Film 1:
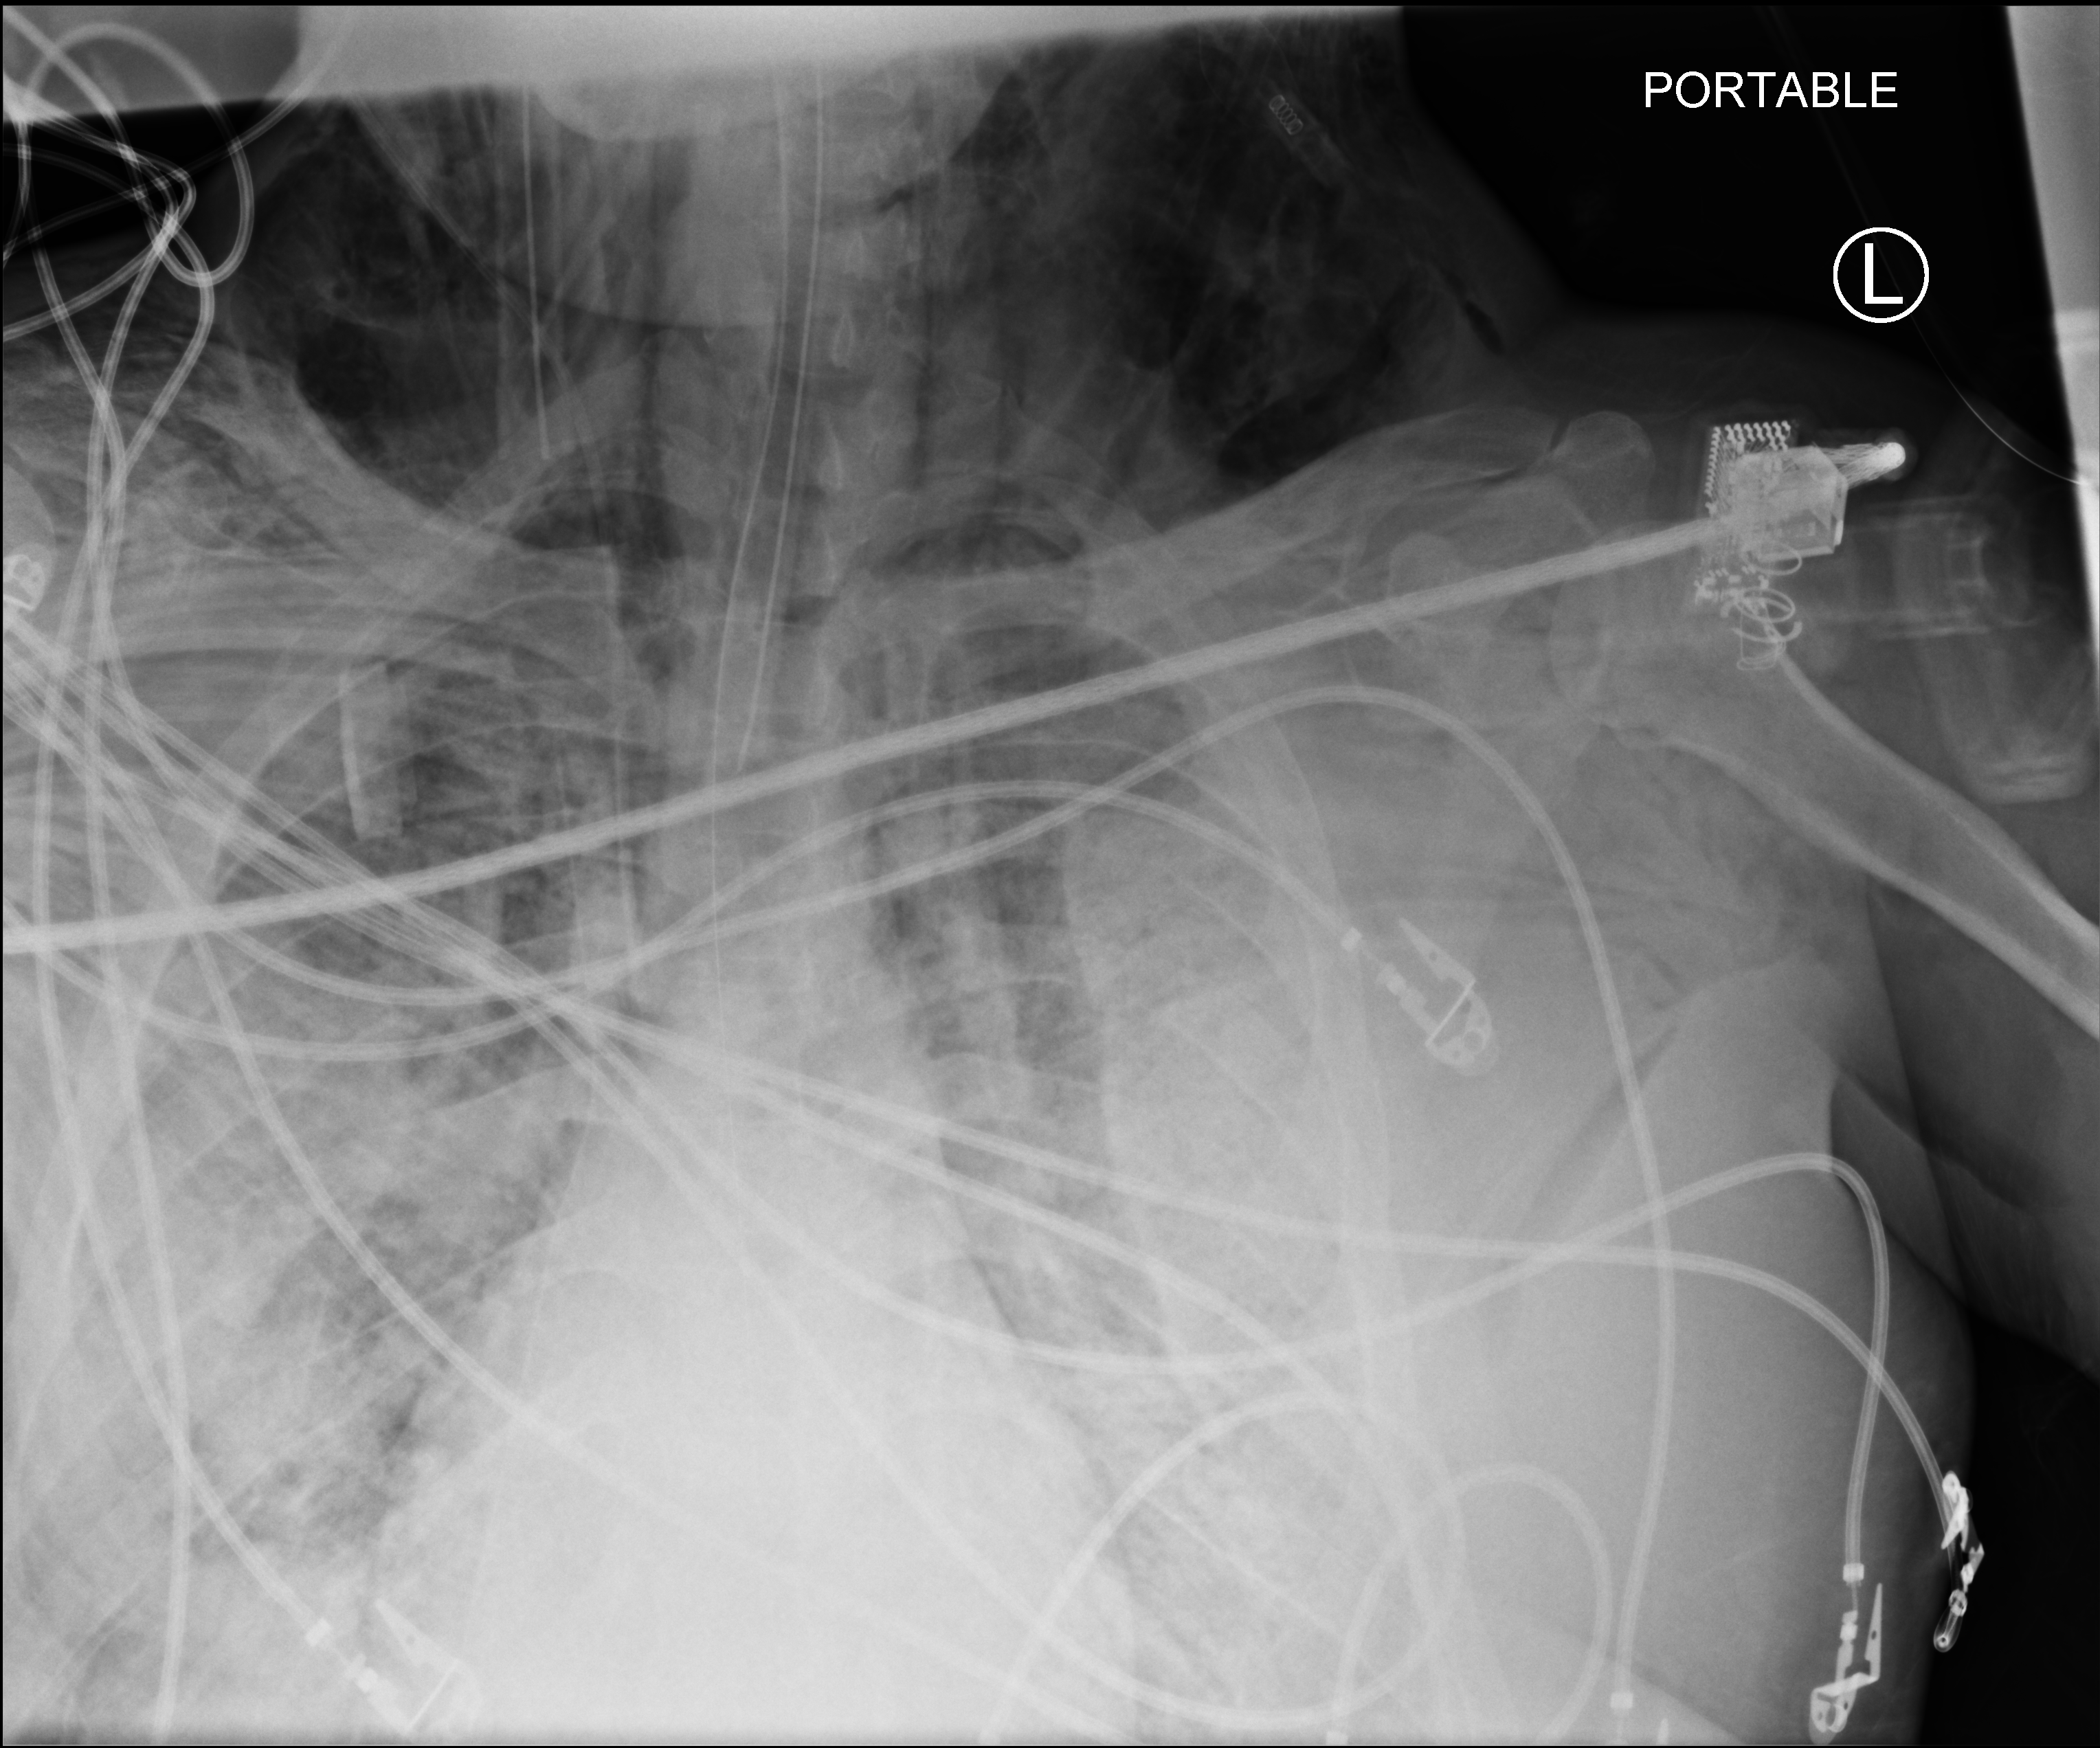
Chest X-ray, frontal view.
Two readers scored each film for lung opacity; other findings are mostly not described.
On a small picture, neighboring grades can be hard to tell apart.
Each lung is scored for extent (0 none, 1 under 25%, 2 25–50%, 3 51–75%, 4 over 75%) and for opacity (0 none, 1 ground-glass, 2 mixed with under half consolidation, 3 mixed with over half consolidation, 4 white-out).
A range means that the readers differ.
Right lung extent 4, opacity 3; left lung extent 4, opacity 3. Mean totals: extent 8 of 8, opacity 6 of 8.
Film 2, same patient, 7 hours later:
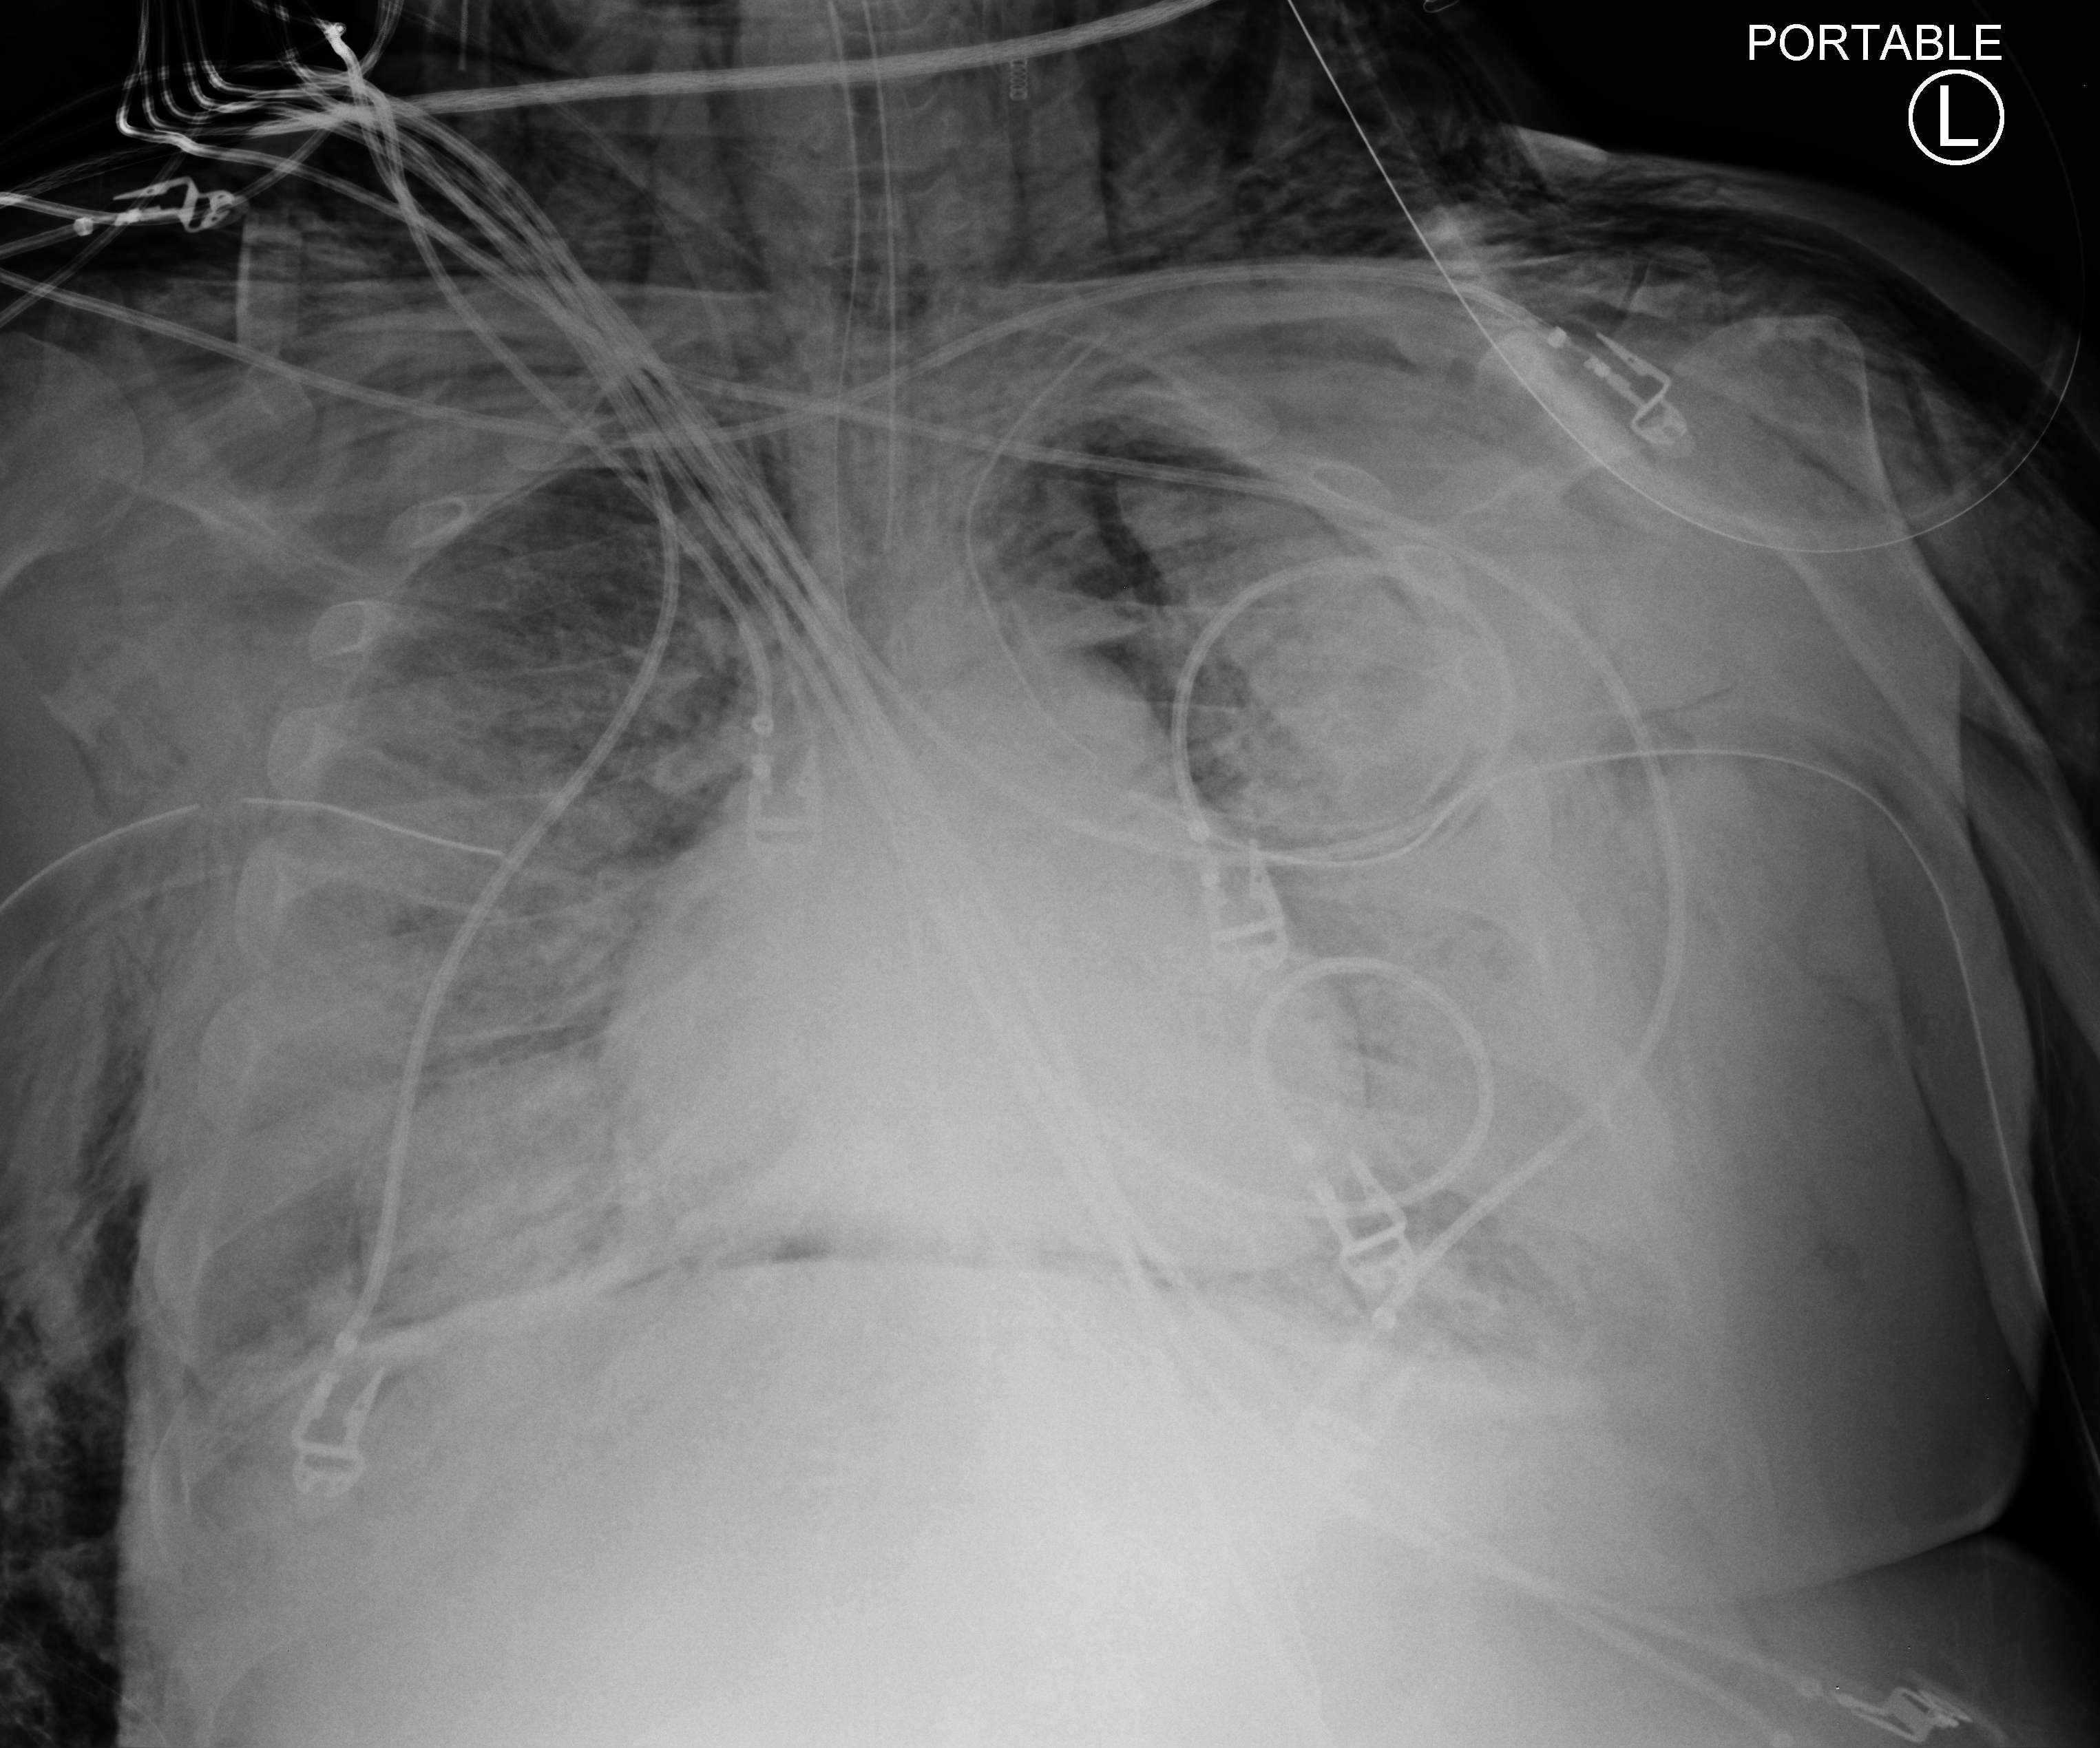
Right lung extent 4, opacity 3; left lung extent 4, opacity 3. Mean totals: extent 8 of 8, opacity 6 of 8.
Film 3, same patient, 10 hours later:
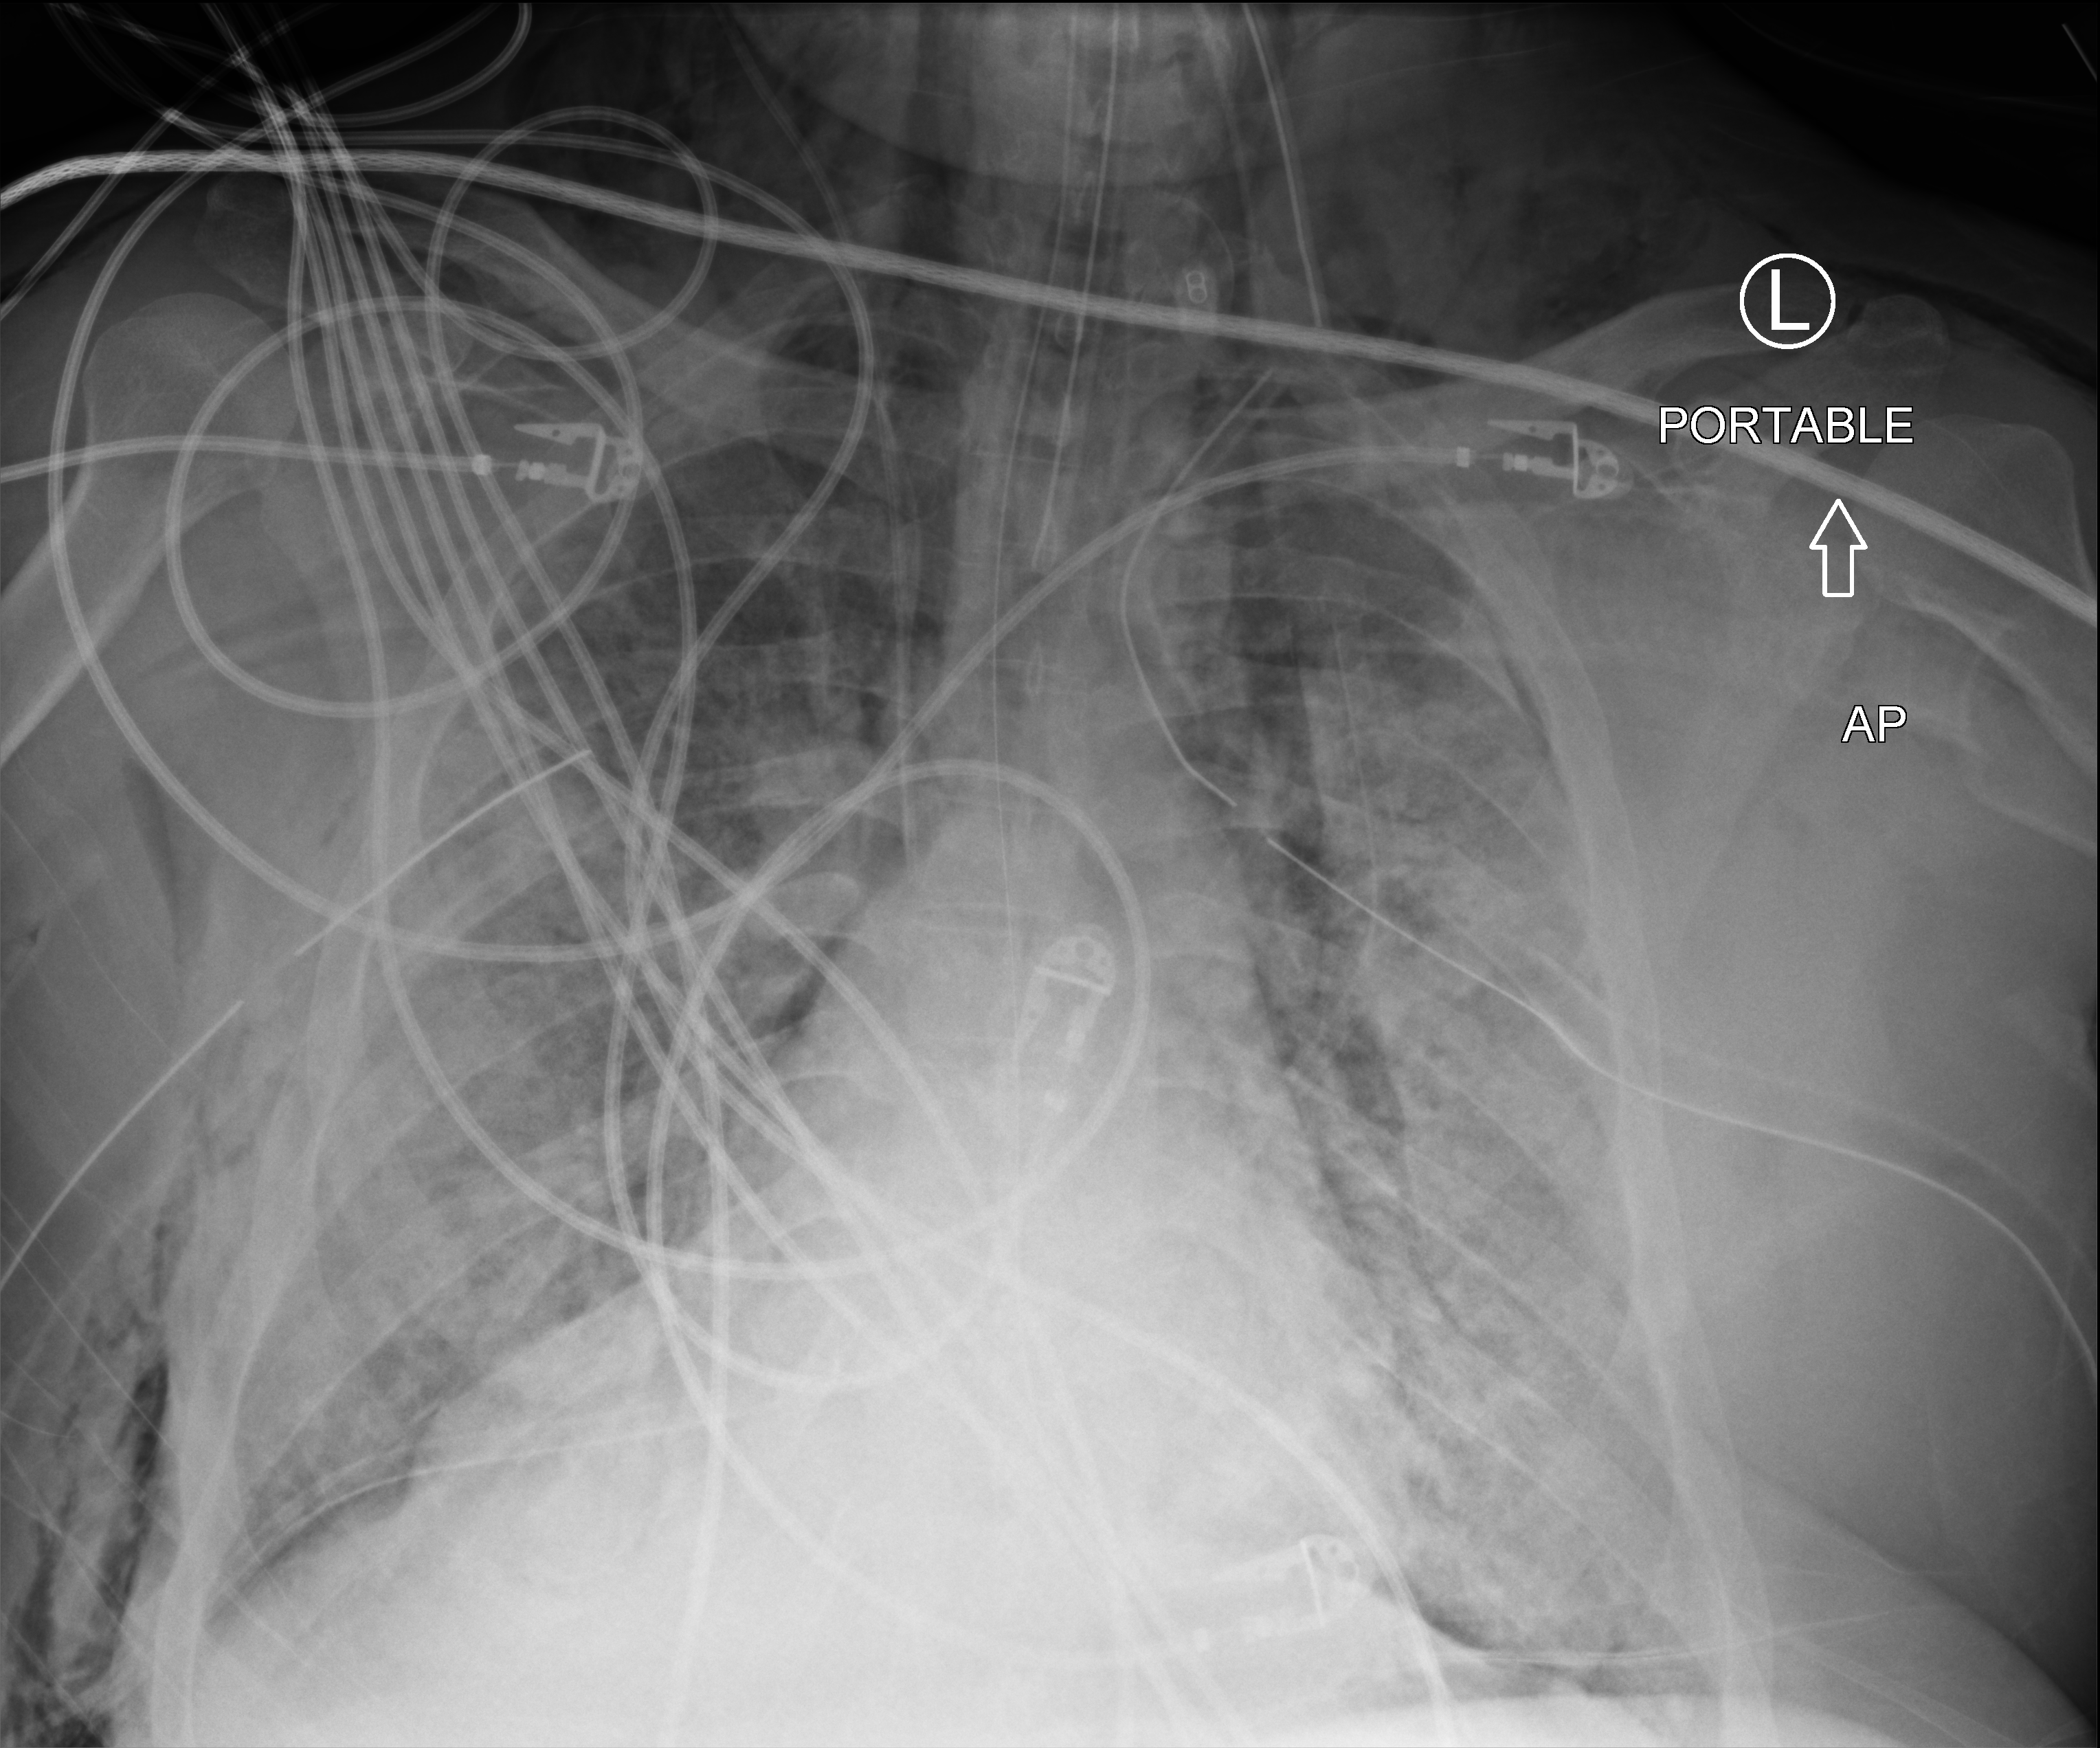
Right lung extent 4, opacity 3; left lung extent 4, opacity 3. Mean totals: extent 8 of 8, opacity 6 of 8.
Mean total extent is 8 of 8 on both the first and the last film.